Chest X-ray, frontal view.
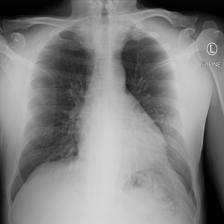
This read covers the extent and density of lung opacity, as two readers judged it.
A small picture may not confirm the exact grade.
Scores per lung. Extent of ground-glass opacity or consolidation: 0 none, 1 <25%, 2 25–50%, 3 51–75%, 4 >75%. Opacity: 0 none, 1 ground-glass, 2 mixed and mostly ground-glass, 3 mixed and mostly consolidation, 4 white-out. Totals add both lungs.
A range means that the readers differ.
Right lung extent 0, opacity 0; left lung extent 0, opacity 0. Mean totals: extent 0 of 8, opacity 0 of 8.